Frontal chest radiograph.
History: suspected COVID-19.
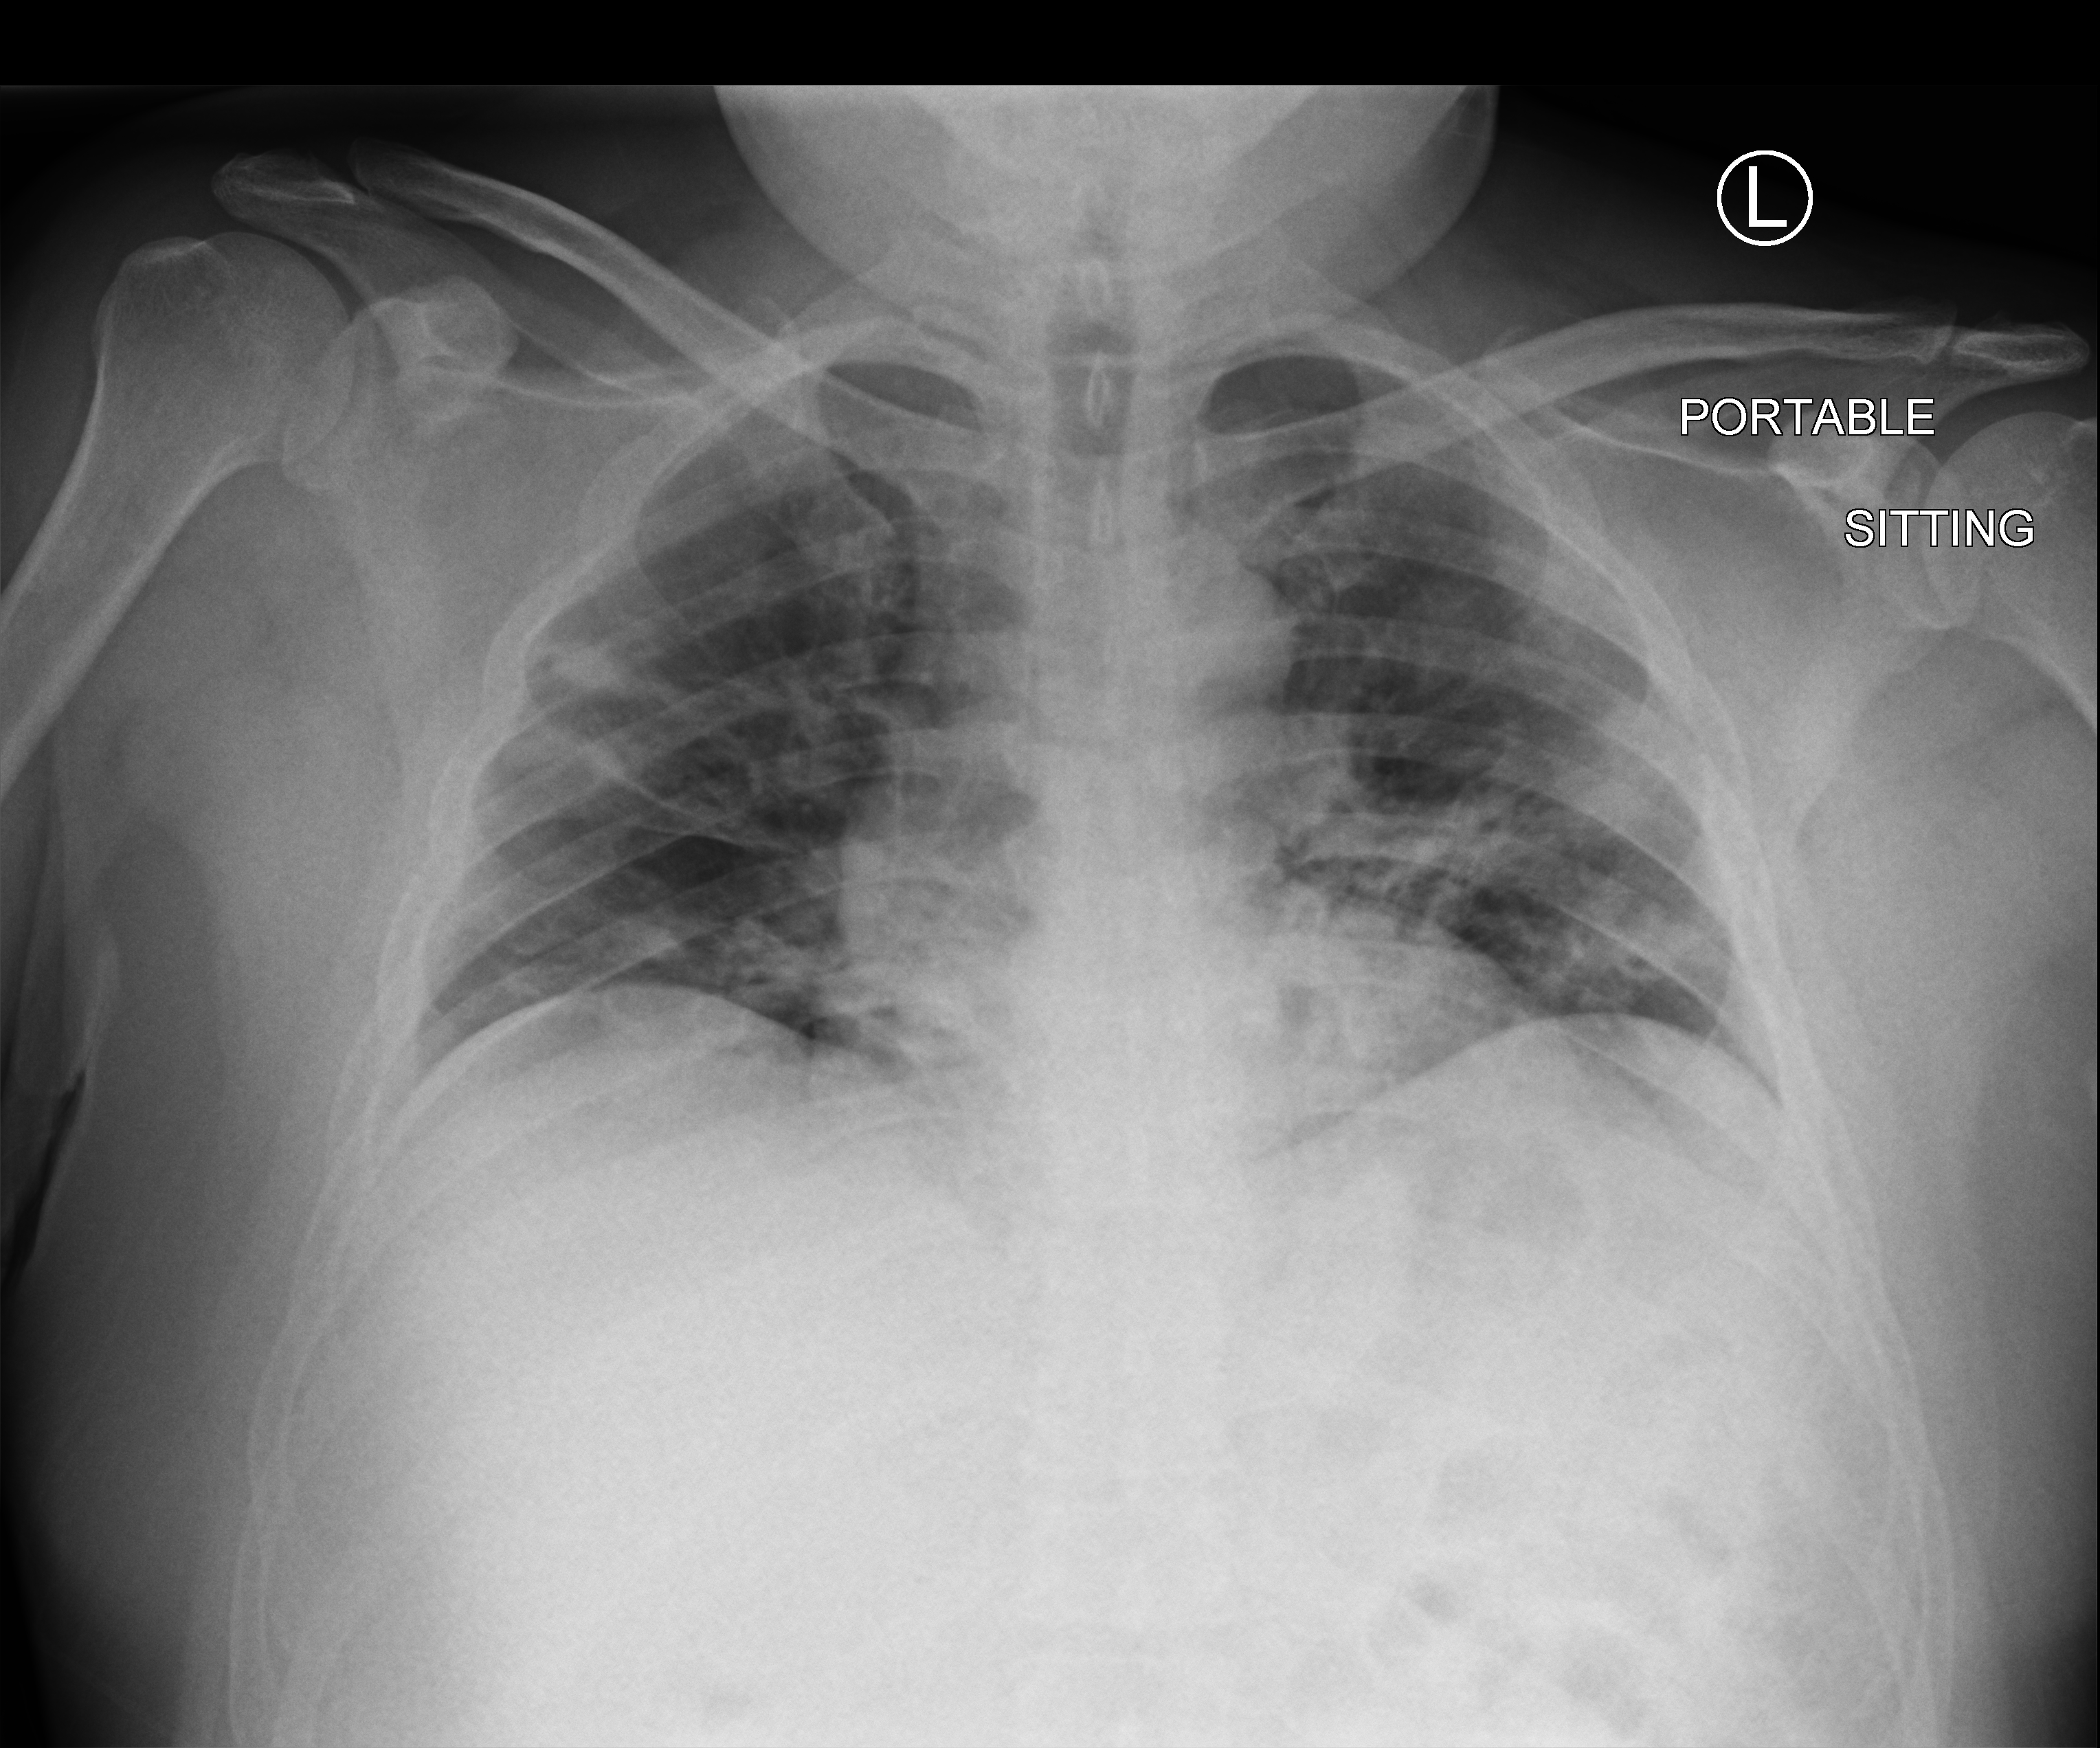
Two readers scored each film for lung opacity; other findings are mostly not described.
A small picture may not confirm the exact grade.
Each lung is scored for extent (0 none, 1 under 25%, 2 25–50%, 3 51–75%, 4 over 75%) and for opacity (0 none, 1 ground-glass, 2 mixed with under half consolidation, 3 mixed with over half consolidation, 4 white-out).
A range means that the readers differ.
Right lung extent 3, opacity 2; left lung extent 3, opacity 2. Mean totals: extent 6 of 8, opacity 4 of 8.